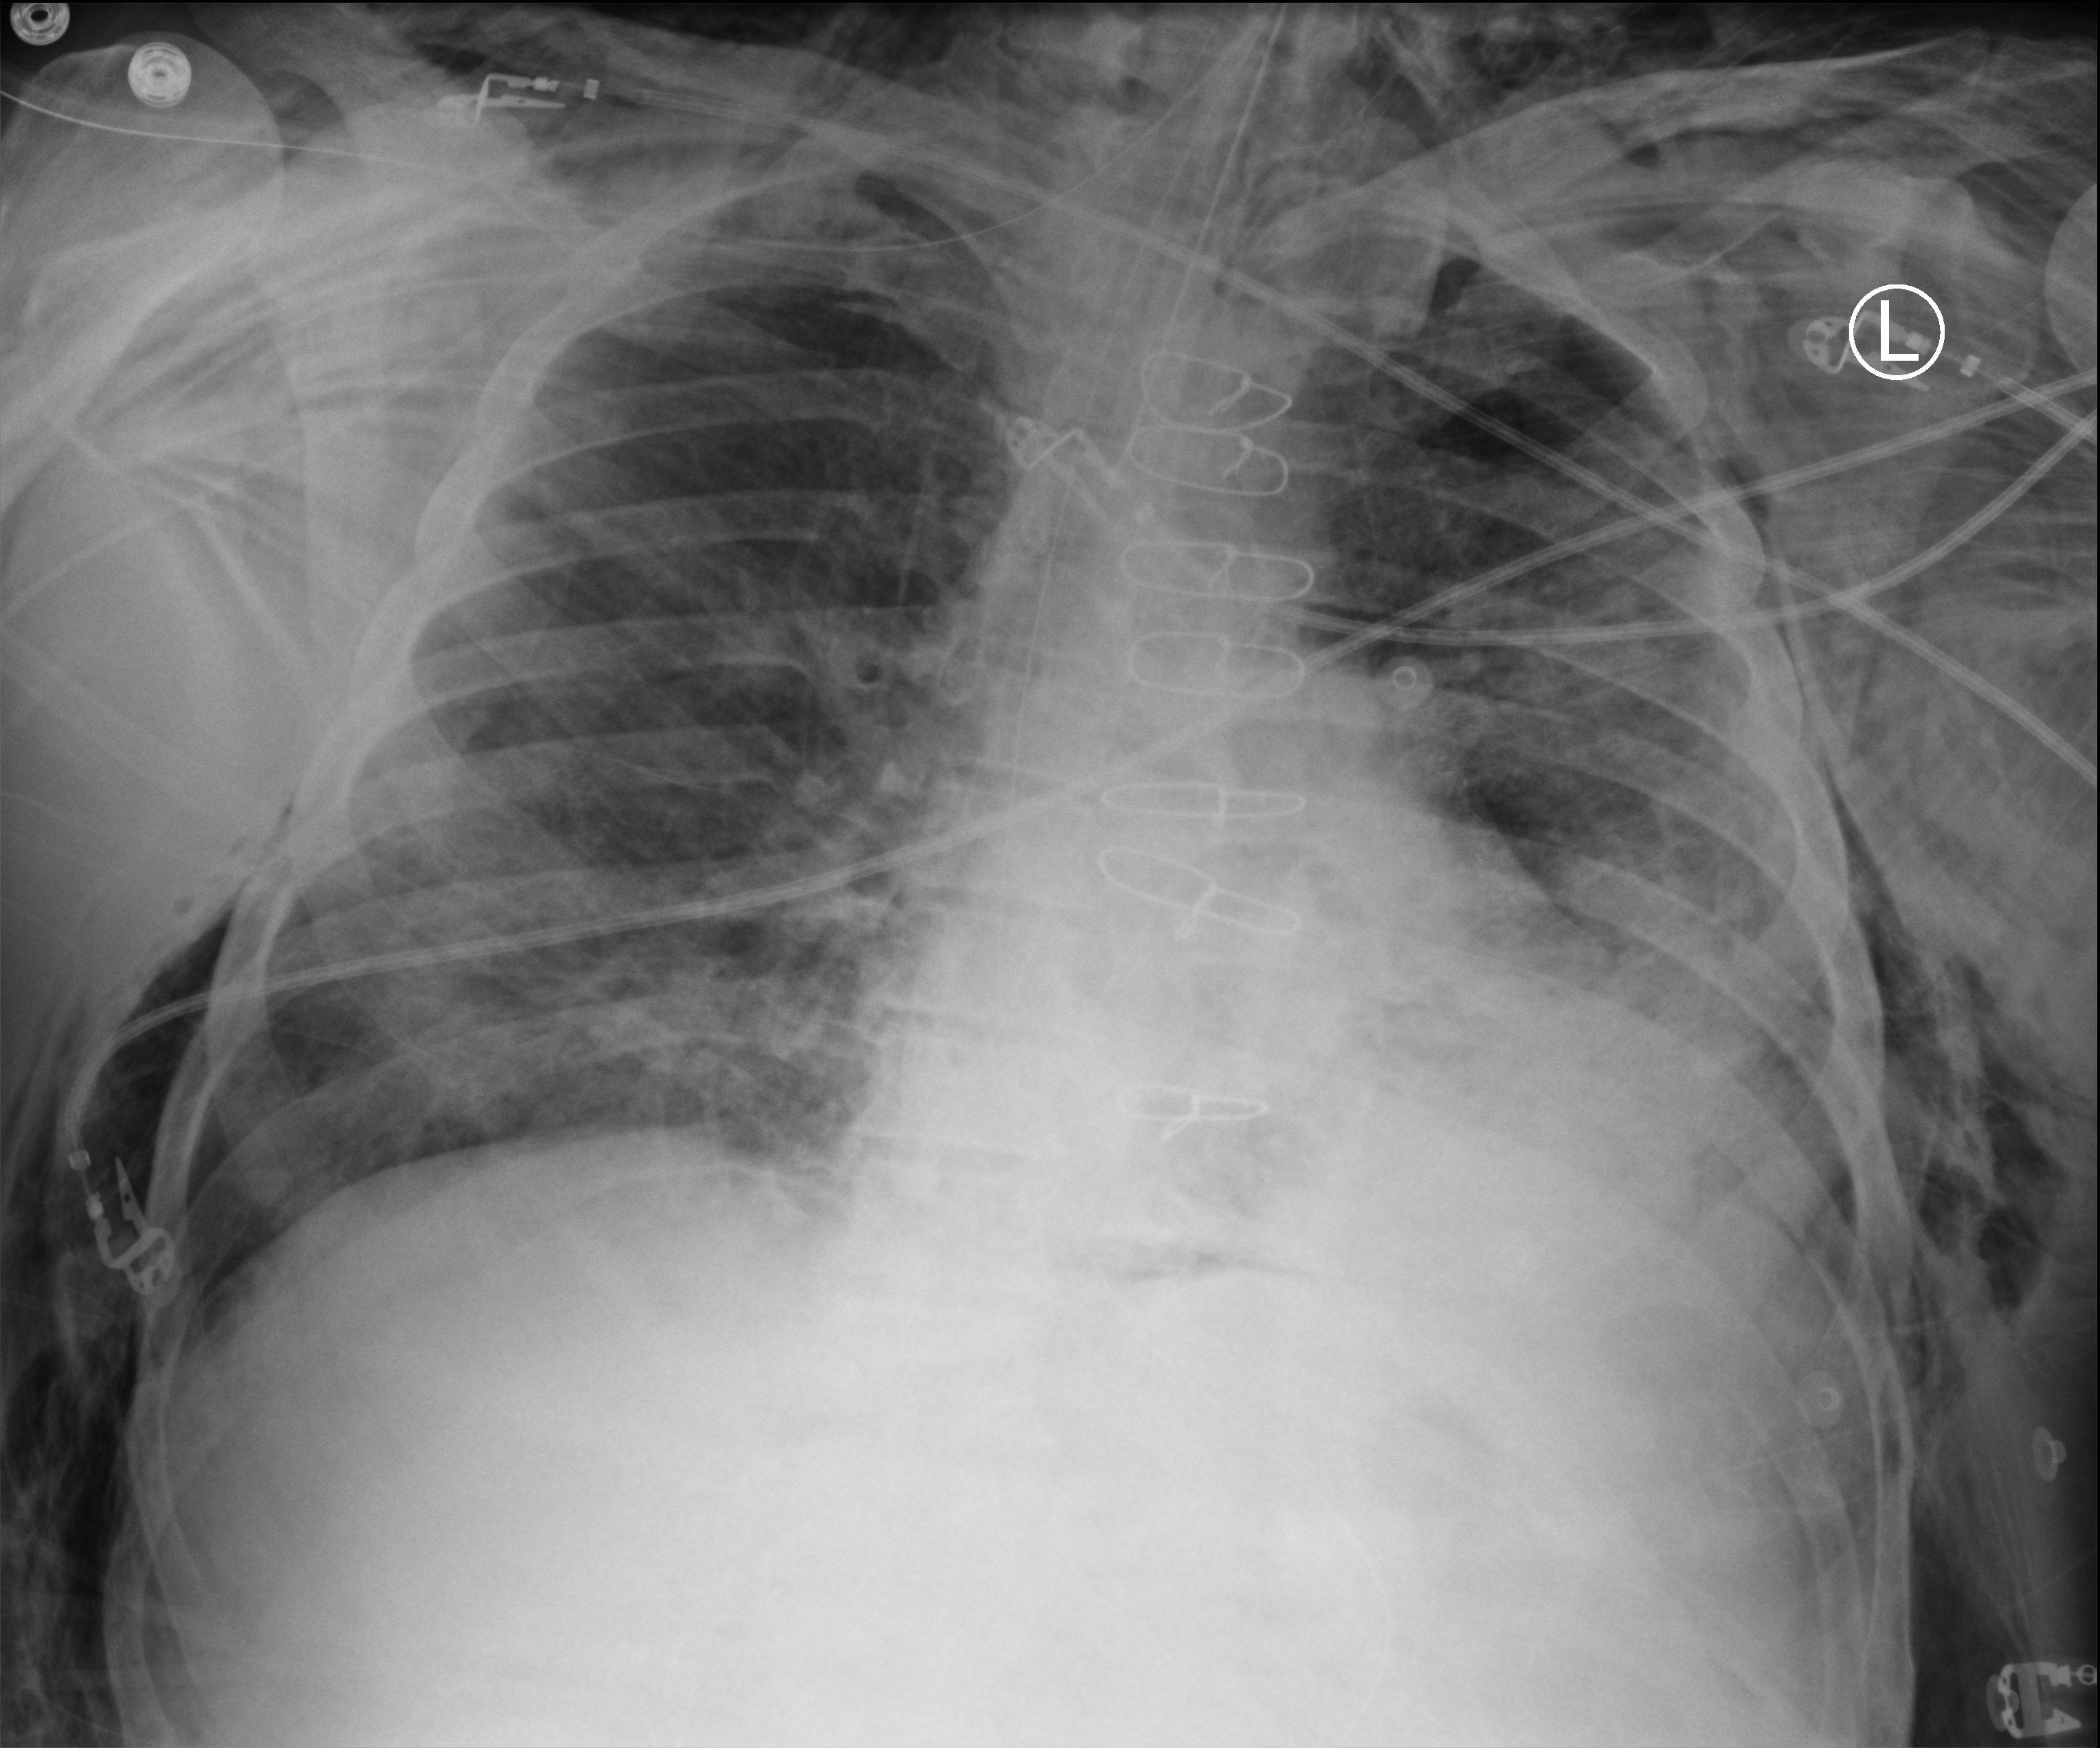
Frontal chest radiograph.
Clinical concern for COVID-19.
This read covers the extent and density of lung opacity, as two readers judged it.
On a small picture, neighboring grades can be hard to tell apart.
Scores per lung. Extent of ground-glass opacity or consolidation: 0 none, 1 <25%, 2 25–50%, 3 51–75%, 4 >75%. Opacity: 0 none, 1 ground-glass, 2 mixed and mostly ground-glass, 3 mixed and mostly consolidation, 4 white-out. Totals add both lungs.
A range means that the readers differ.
Right lung extent 2, opacity 1; left lung extent 3, opacity 3. Mean totals: extent 5 of 8, opacity 4 of 8.